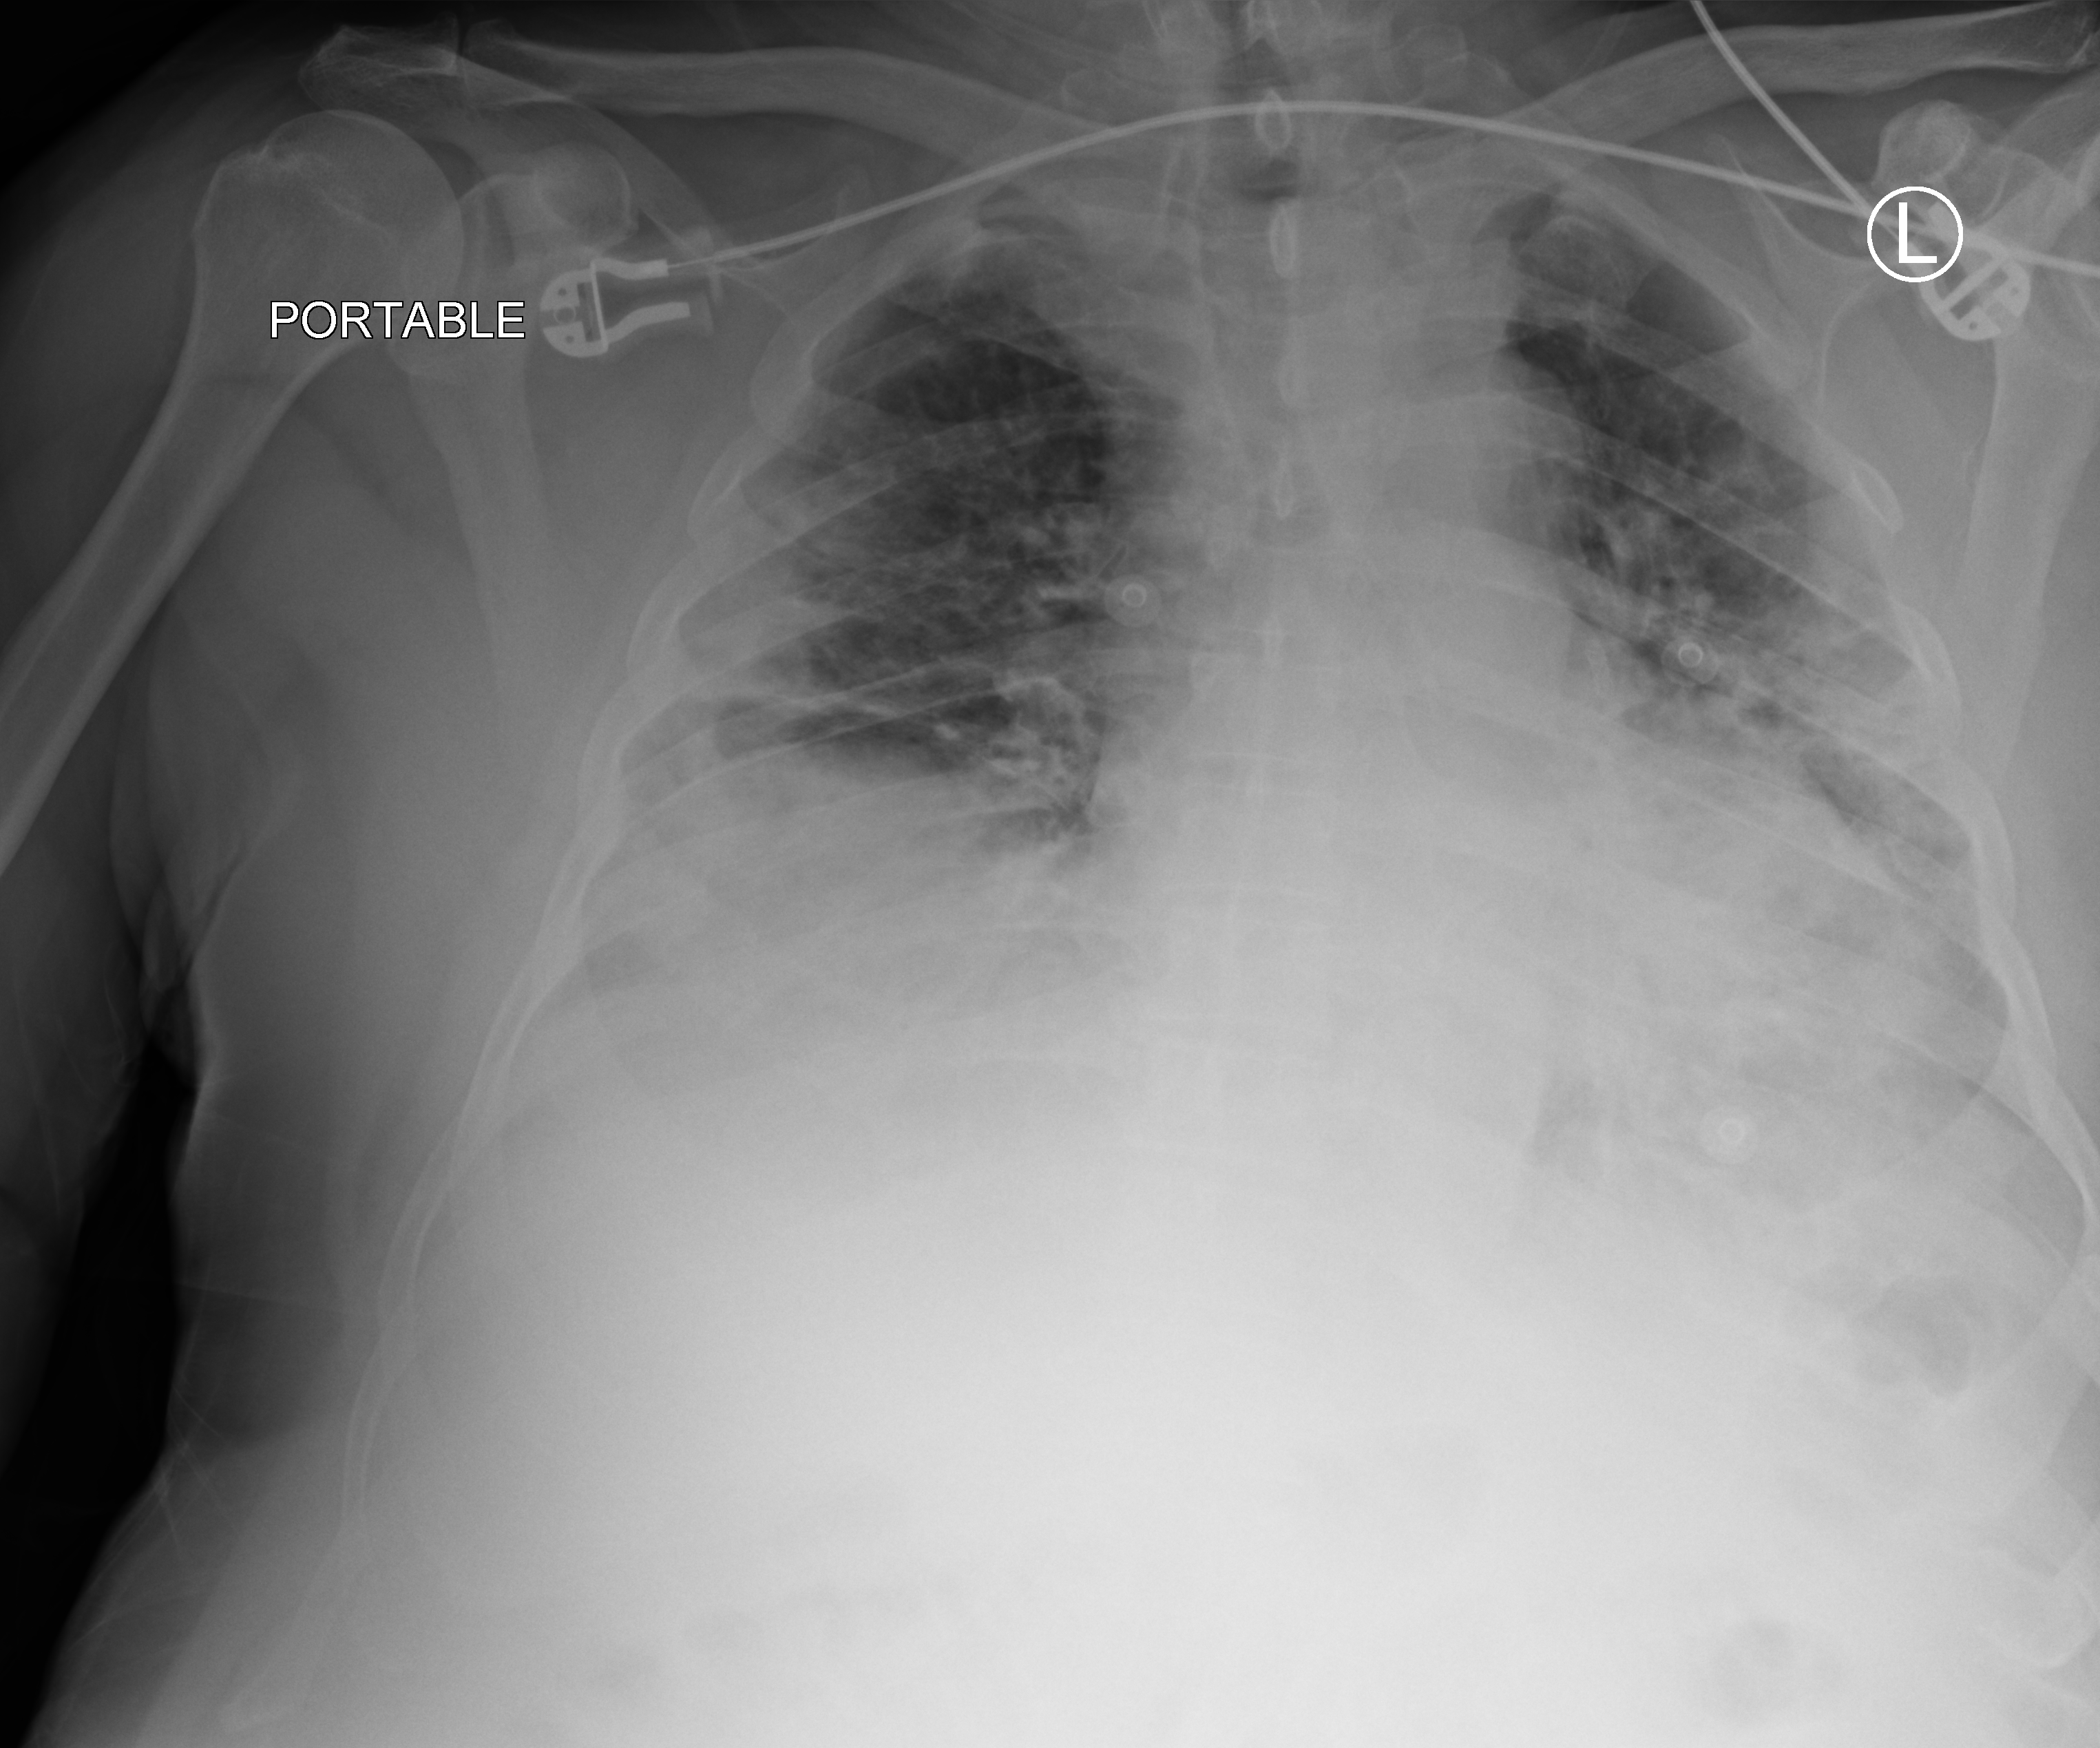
Frontal chest radiograph.
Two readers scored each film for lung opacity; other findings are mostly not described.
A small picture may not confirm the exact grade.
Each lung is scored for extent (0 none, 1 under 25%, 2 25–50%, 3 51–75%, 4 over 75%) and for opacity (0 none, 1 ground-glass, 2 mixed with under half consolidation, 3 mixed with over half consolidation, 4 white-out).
Reader 1: extent right 2, left 3 (total 5); opacity right 3, left 3 (total 6).
Reader 2: extent right 2, left 2 (total 4); opacity right 3, left 3 (total 6).